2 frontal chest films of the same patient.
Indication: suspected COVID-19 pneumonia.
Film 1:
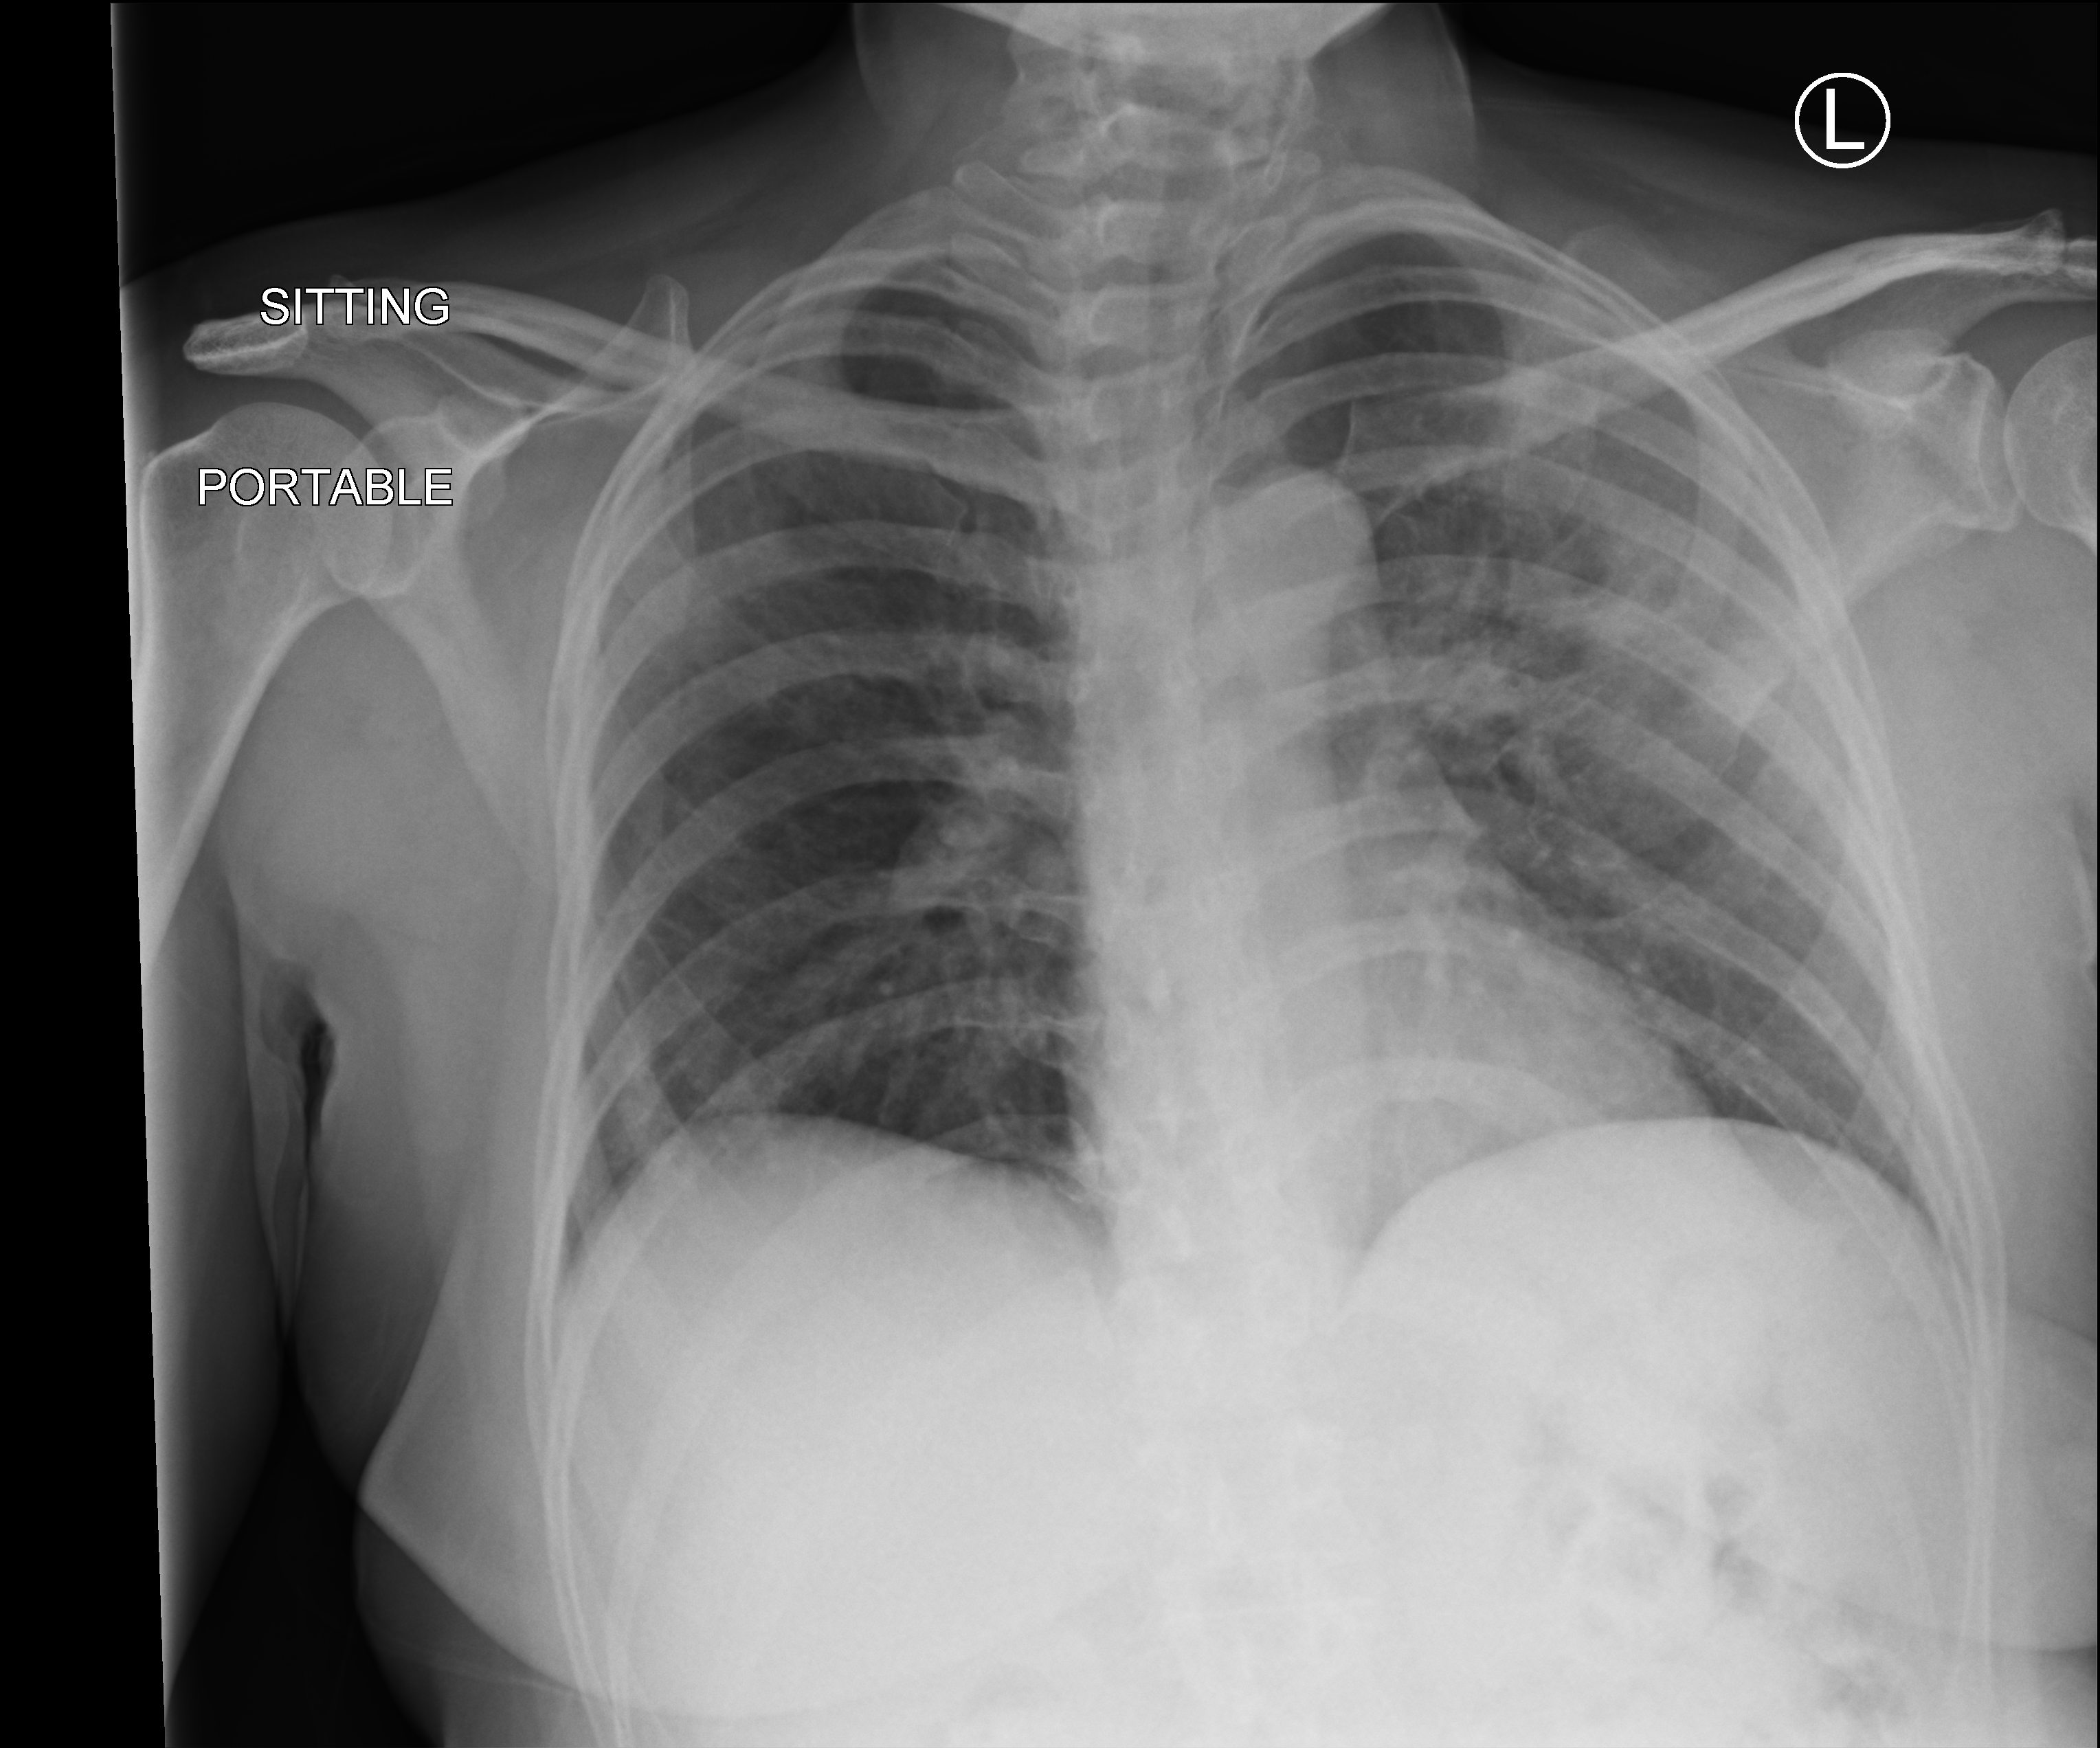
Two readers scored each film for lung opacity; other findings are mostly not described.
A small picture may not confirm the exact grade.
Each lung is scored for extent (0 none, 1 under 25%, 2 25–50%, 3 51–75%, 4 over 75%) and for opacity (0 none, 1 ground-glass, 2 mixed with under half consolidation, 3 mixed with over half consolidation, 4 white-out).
Reader 1: extent right 1, left 2 (total 3); opacity right 1, left 1 (total 2).
Reader 2: extent right 1, left 3 (total 4); opacity right 1, left 1 (total 2).
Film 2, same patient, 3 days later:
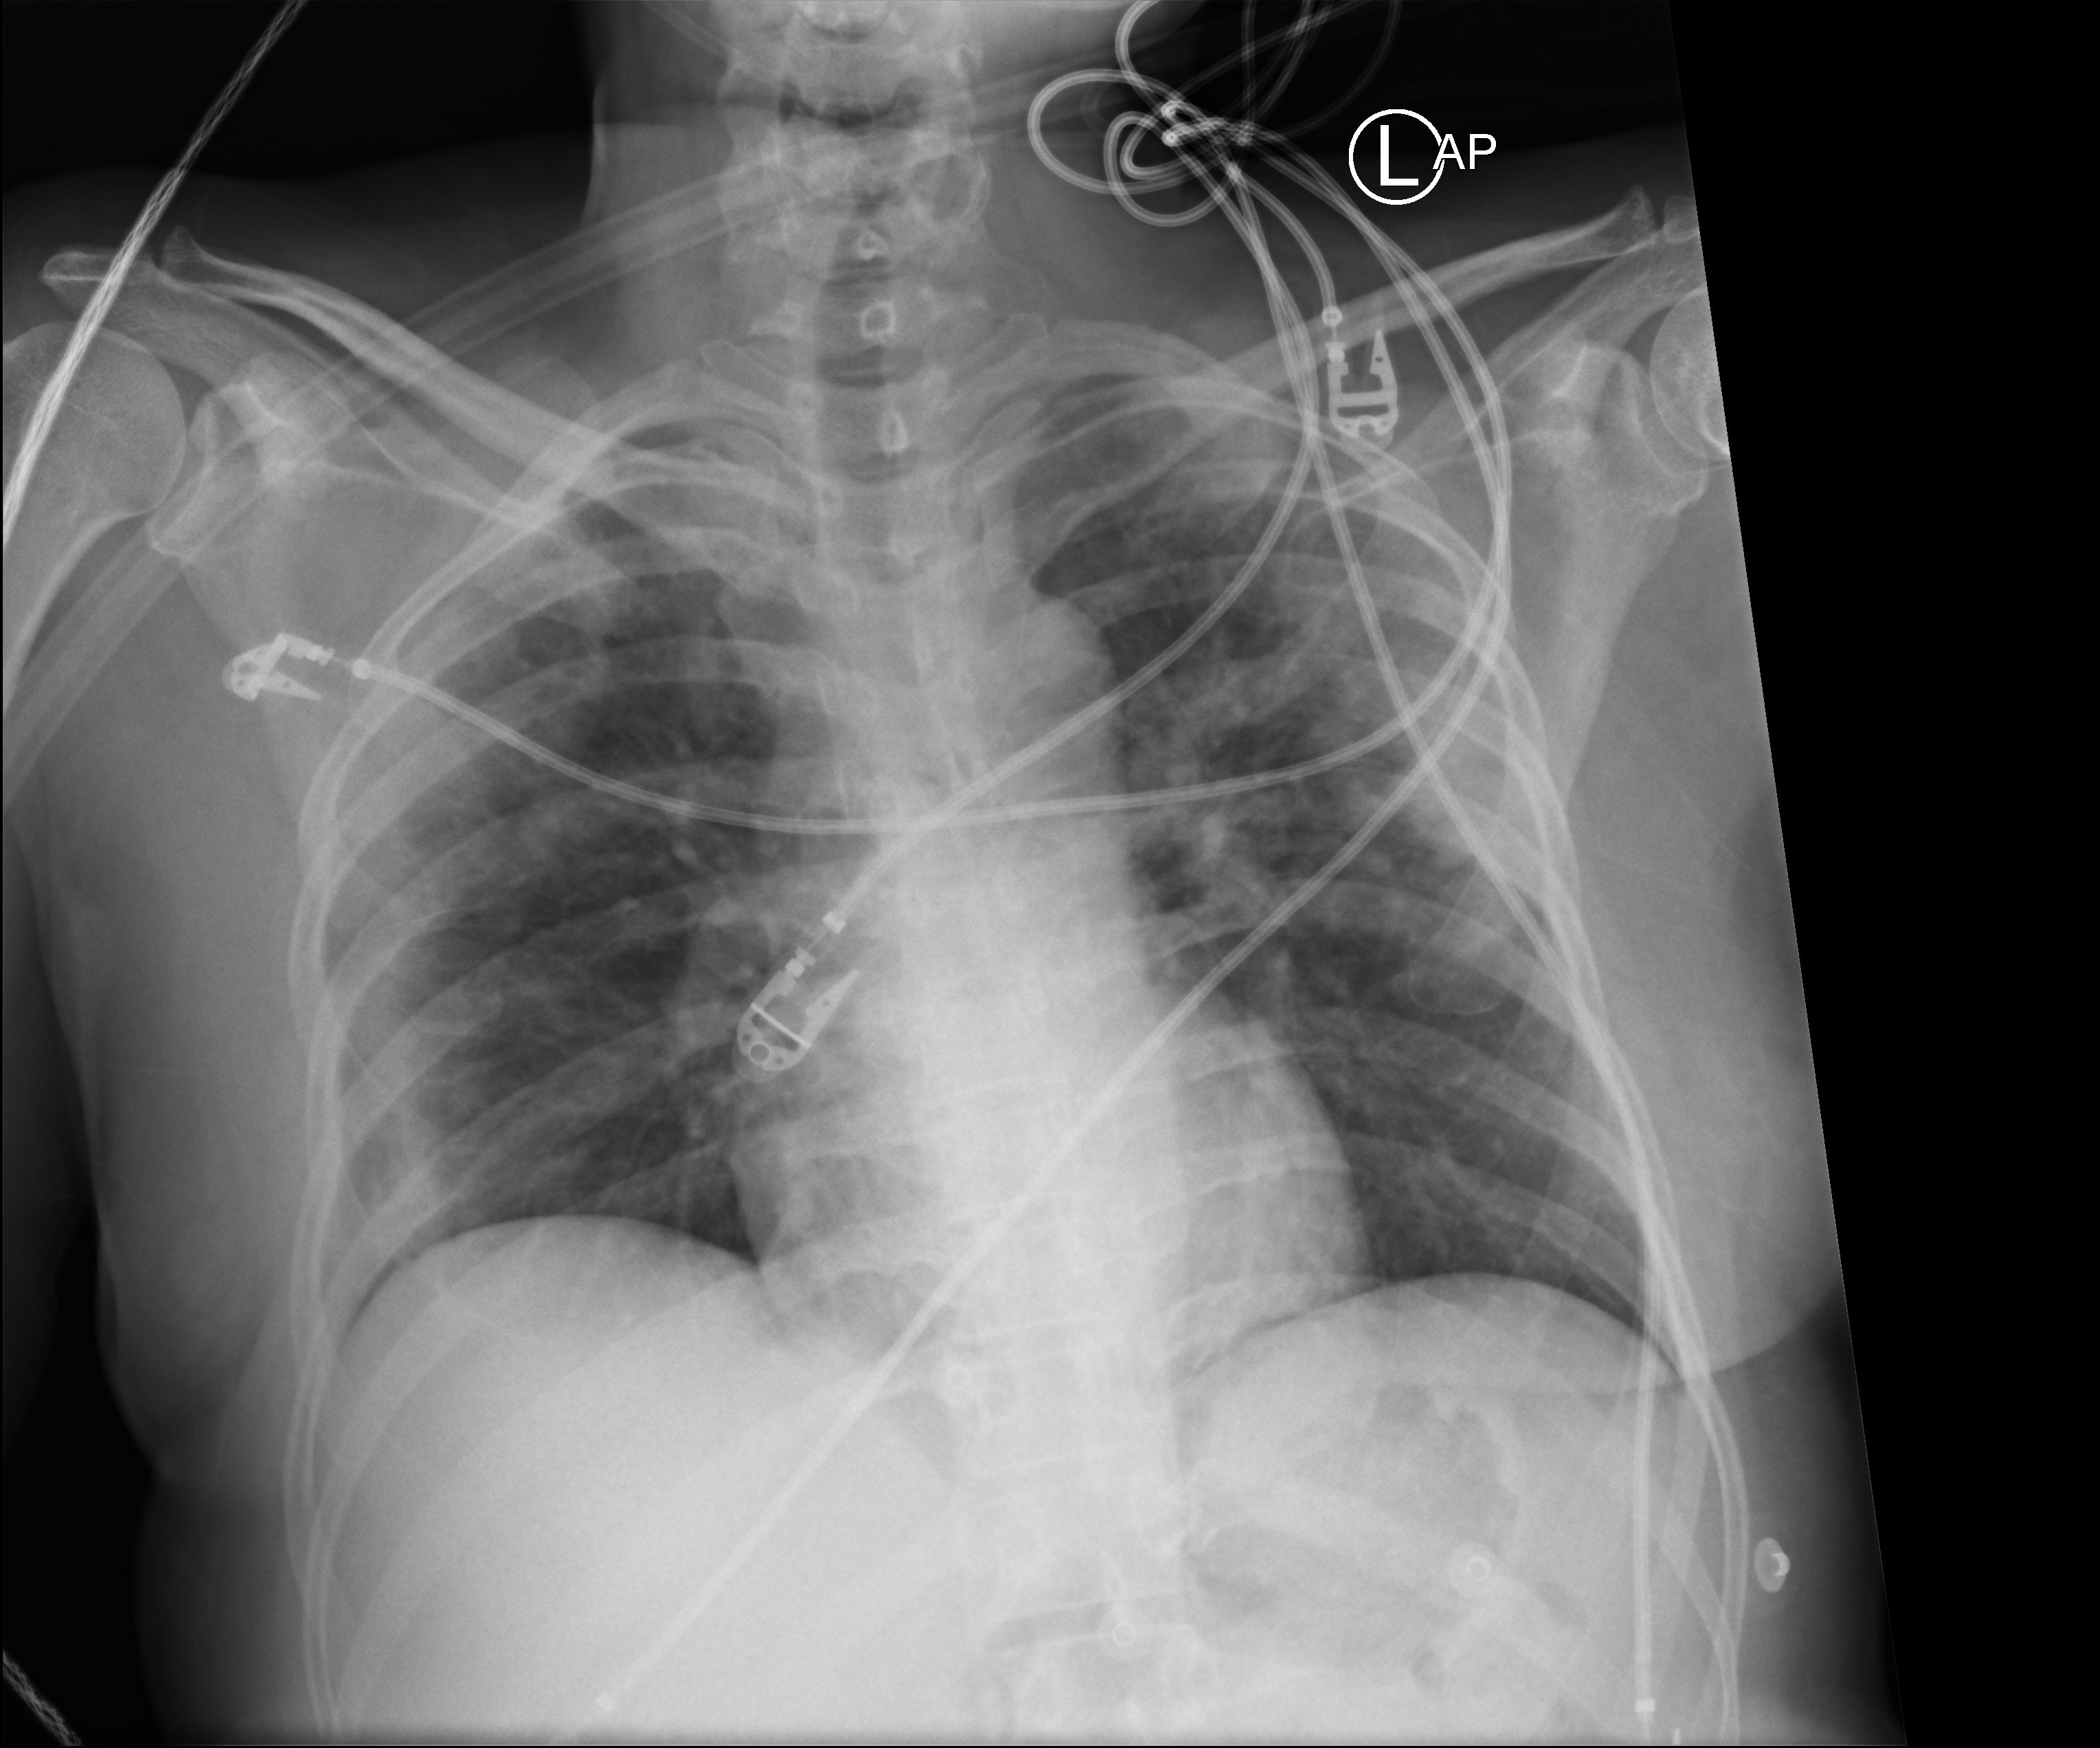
Reader 1: extent right 1, left 2 (total 3); opacity right 1, left 2 (total 3).
Reader 2: extent right 2, left 2 (total 4); opacity right 1, left 1 (total 2).
Mean total extent is 3.5 of 8 on both the first and the last film.